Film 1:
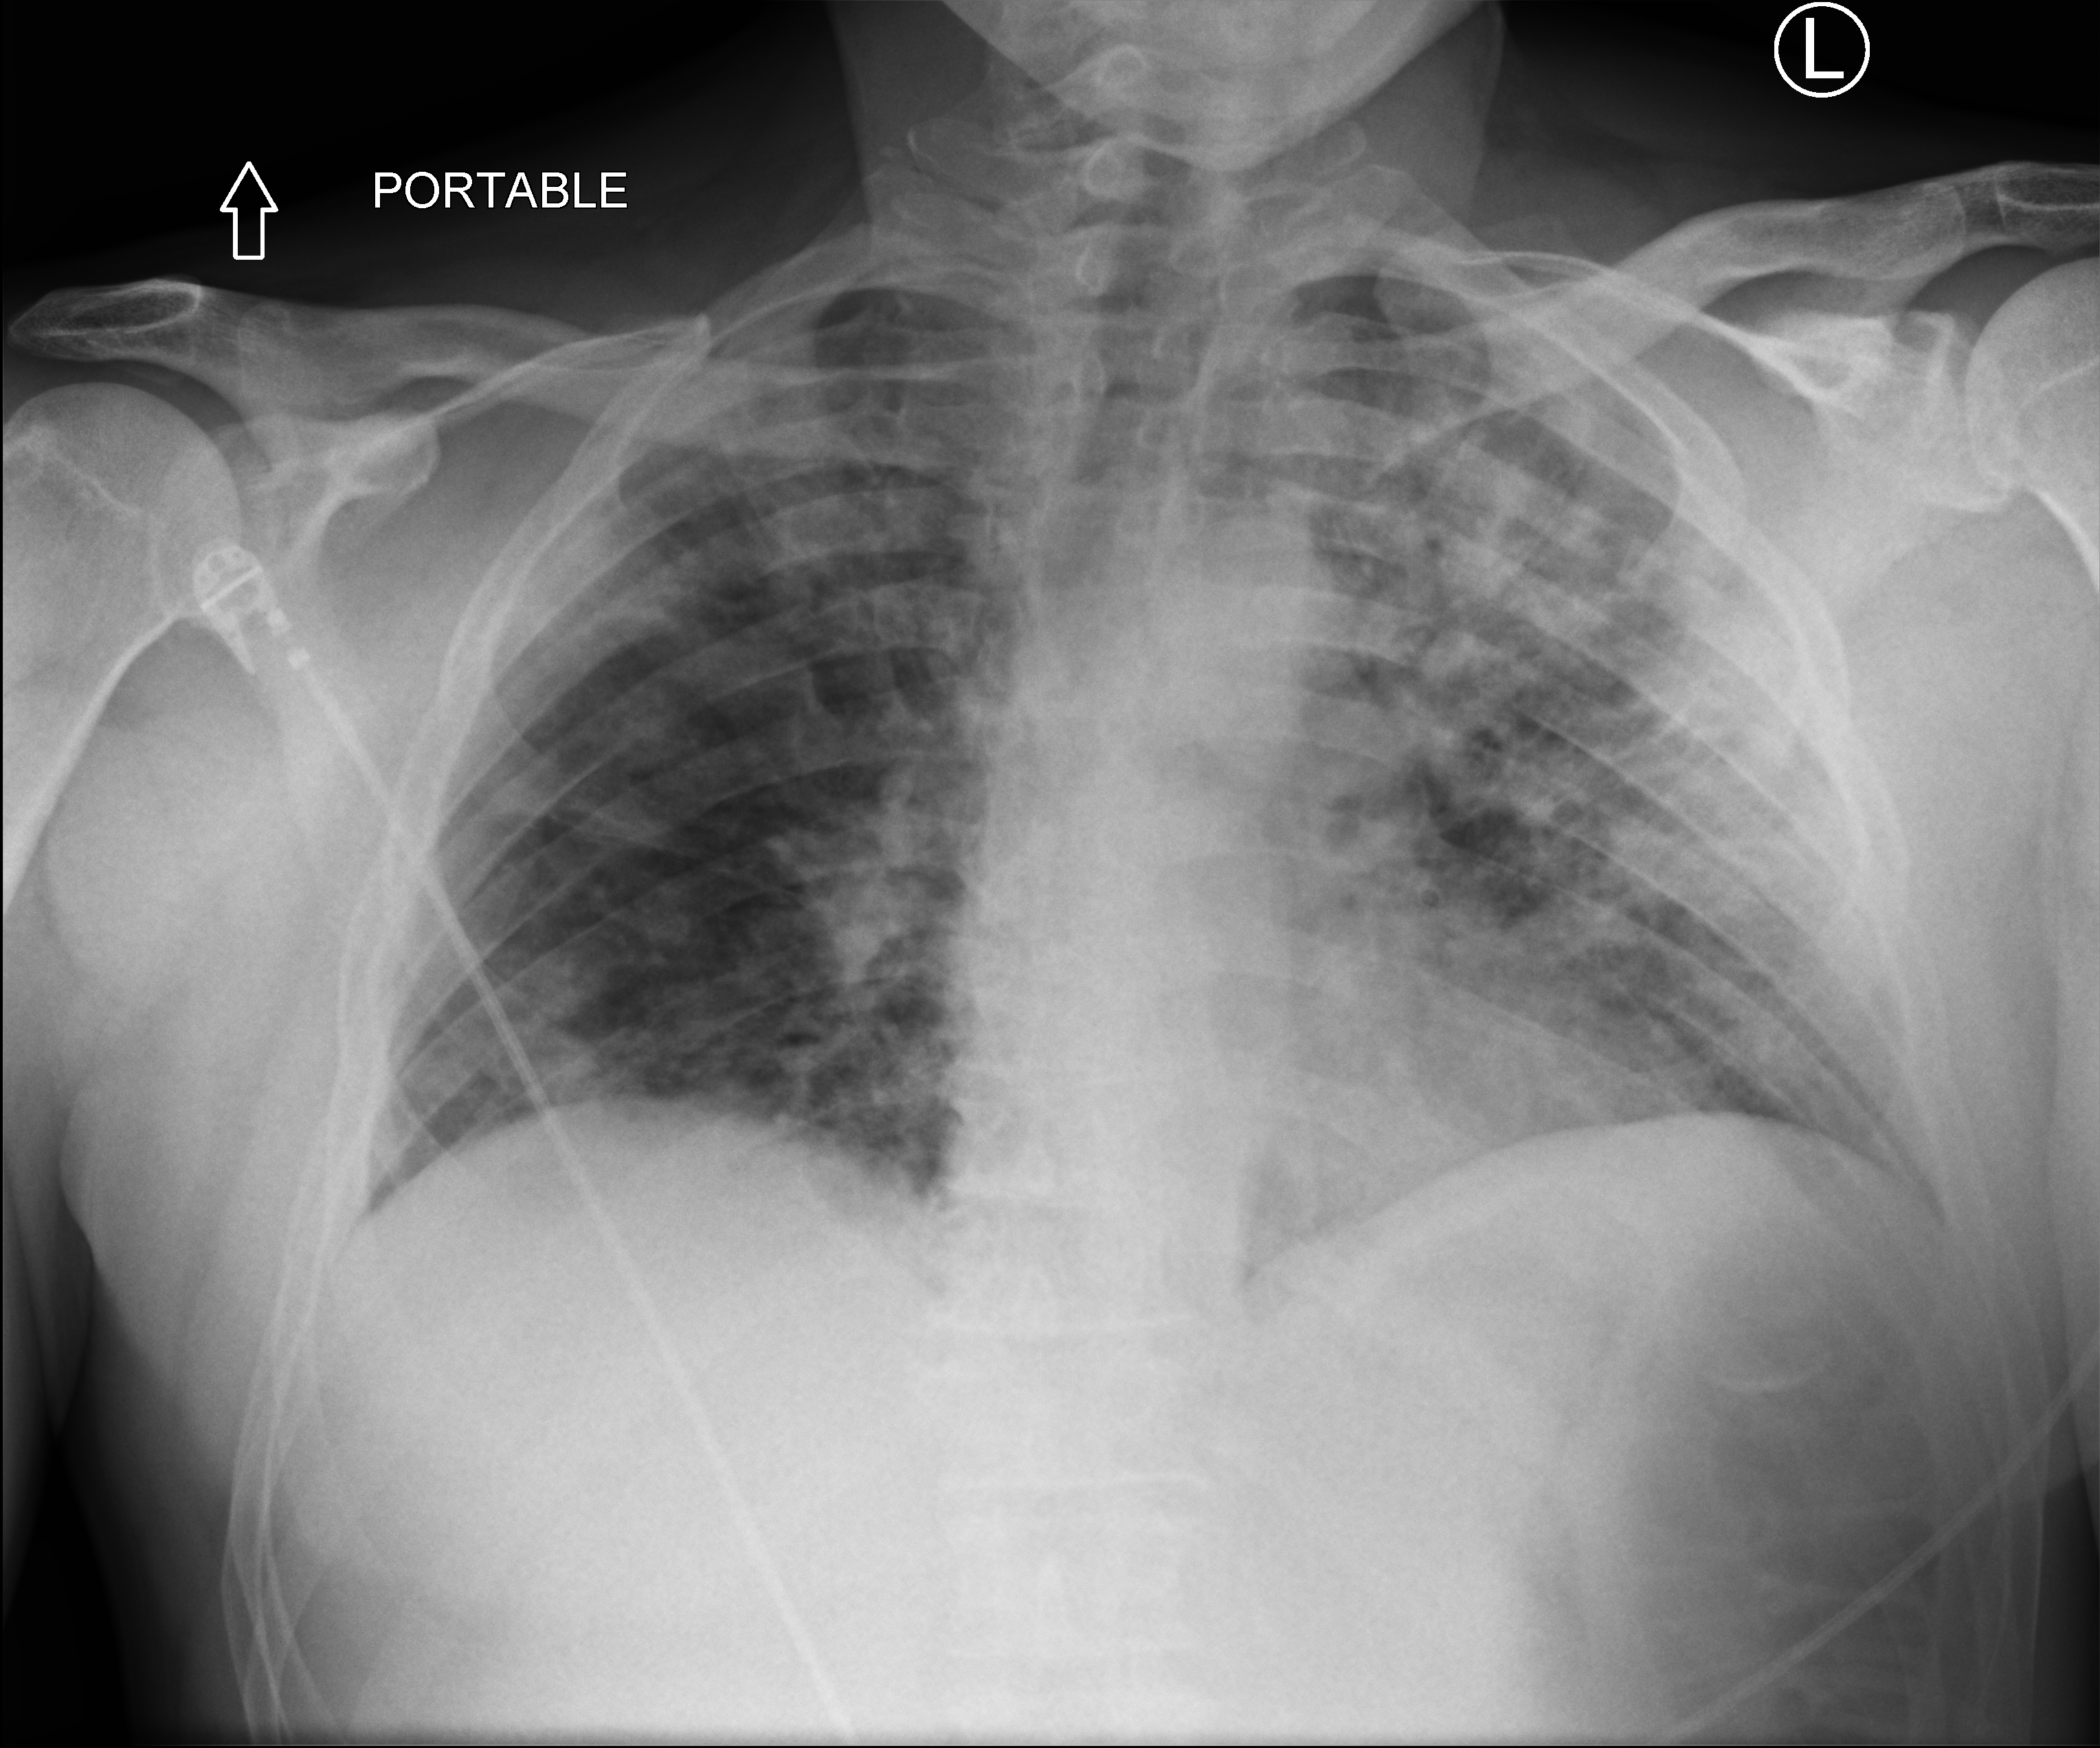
Frontal chest film.
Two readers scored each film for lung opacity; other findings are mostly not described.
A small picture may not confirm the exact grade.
Right lung: one reader saw mixed opacity, mostly ground-glass, involving 51–75%; the other saw mixed opacity, mostly consolidation, involving 25–50%. Left lung: mixed opacity, mostly consolidation, involving over 75%.
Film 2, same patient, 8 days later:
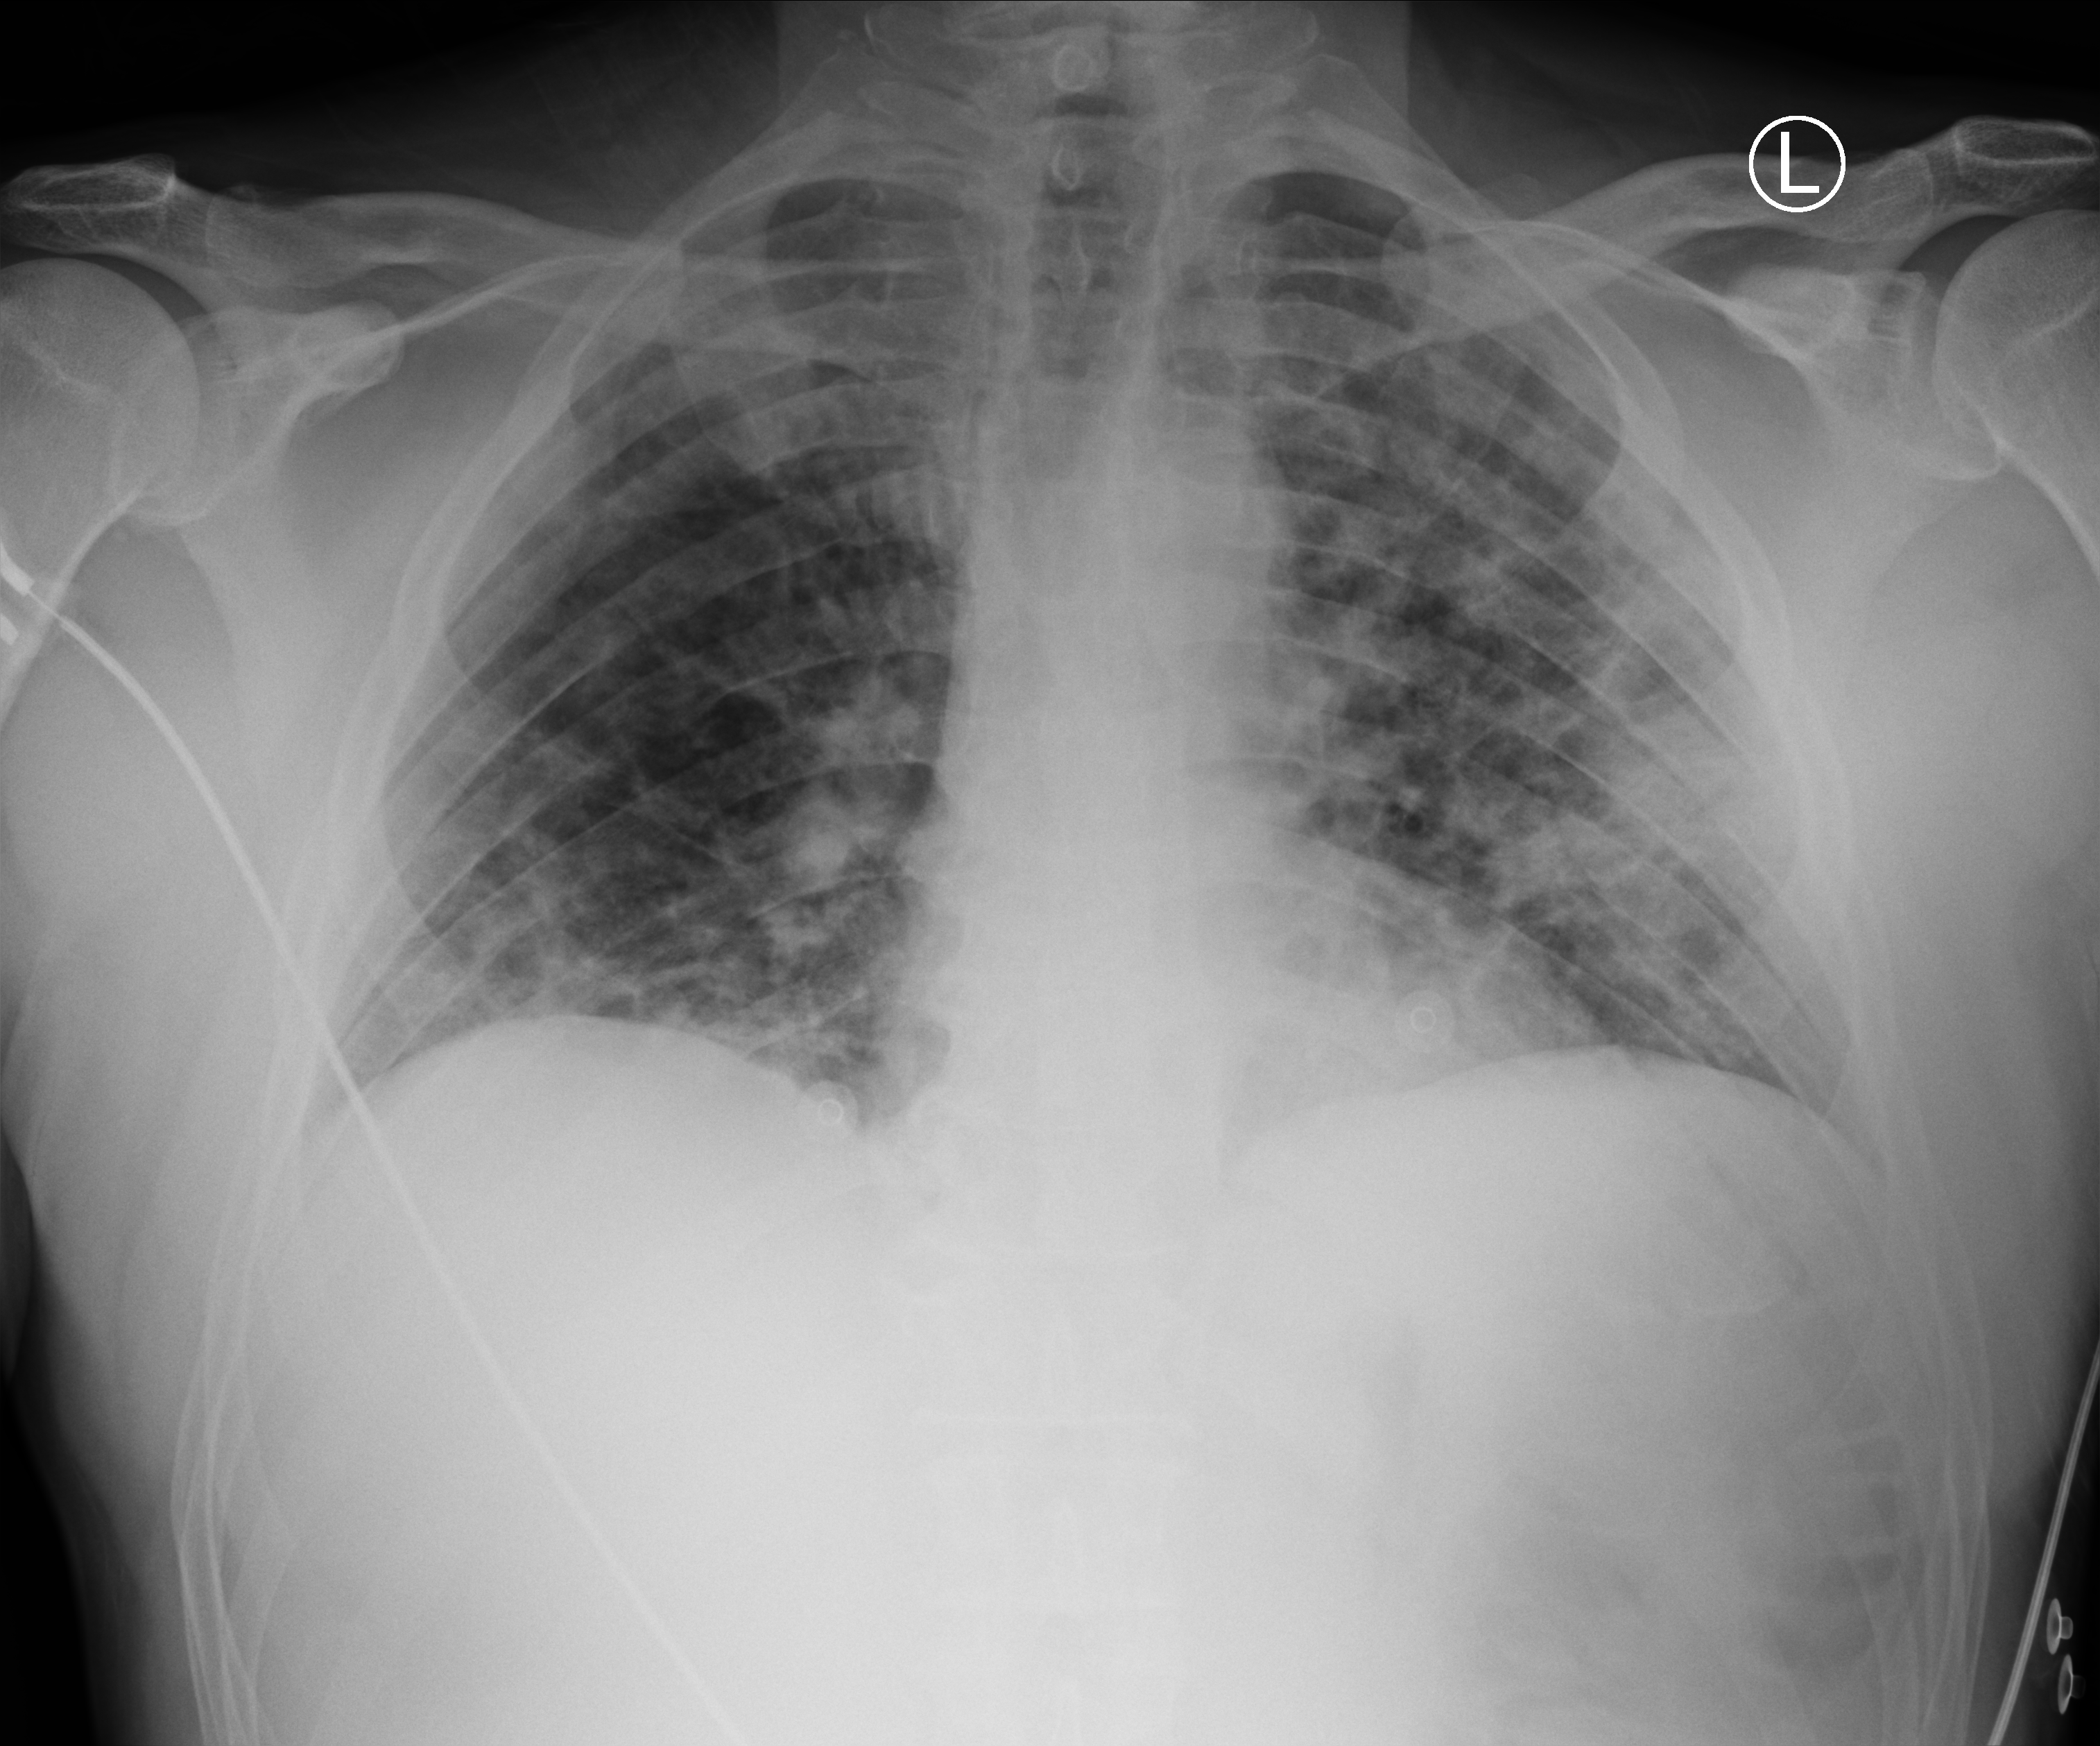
Right lung: one reader saw mixed opacity, mostly ground-glass, involving 25–50%; the other saw mixed opacity, mostly consolidation, involving 25–50%. Left lung: one reader saw mixed opacity, mostly ground-glass, involving over 75%; the other saw mixed opacity, mostly consolidation, involving over 75%.
From the first film to the last, mean total extent fell from 6.5 to 6 of 8.